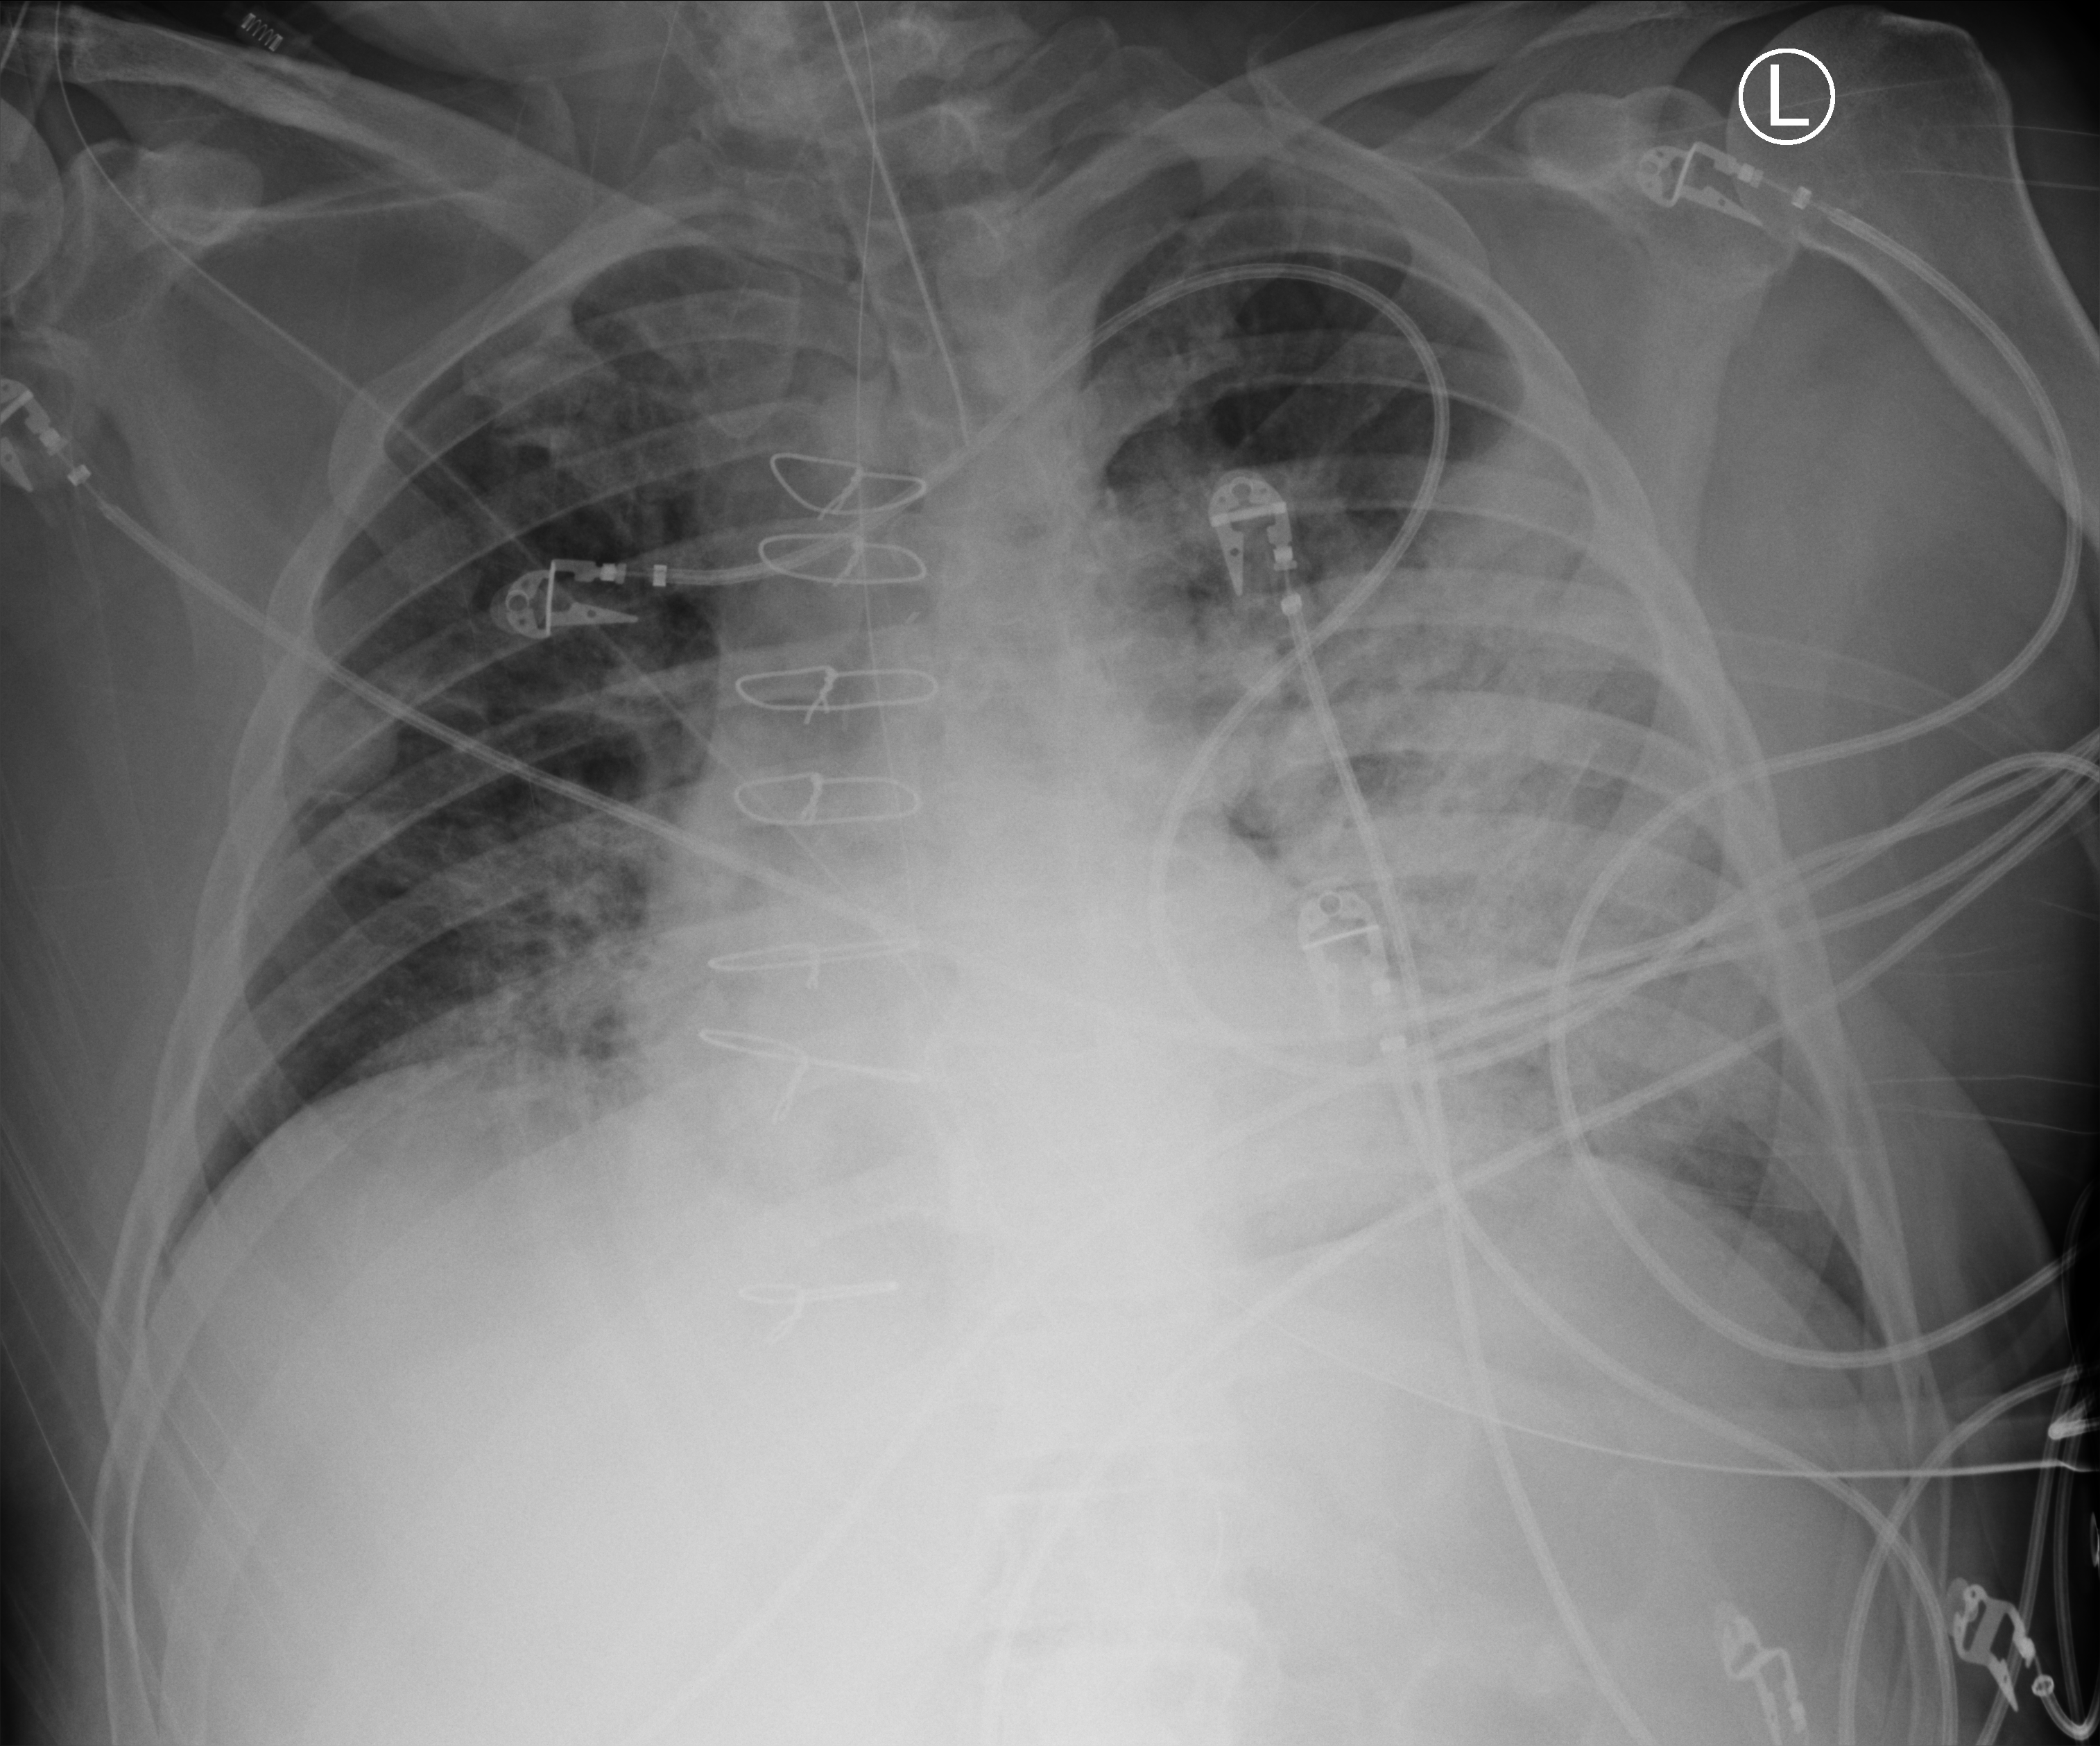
Frontal chest radiograph.
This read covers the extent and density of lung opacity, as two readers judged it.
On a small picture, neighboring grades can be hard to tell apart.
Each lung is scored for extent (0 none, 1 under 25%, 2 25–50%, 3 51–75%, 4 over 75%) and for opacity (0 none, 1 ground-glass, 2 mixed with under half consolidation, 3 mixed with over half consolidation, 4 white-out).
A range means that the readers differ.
Right lung extent 1–2, opacity 1–2; left lung extent 3, opacity 3. Mean totals: extent 4.5 of 8, opacity 4.5 of 8.